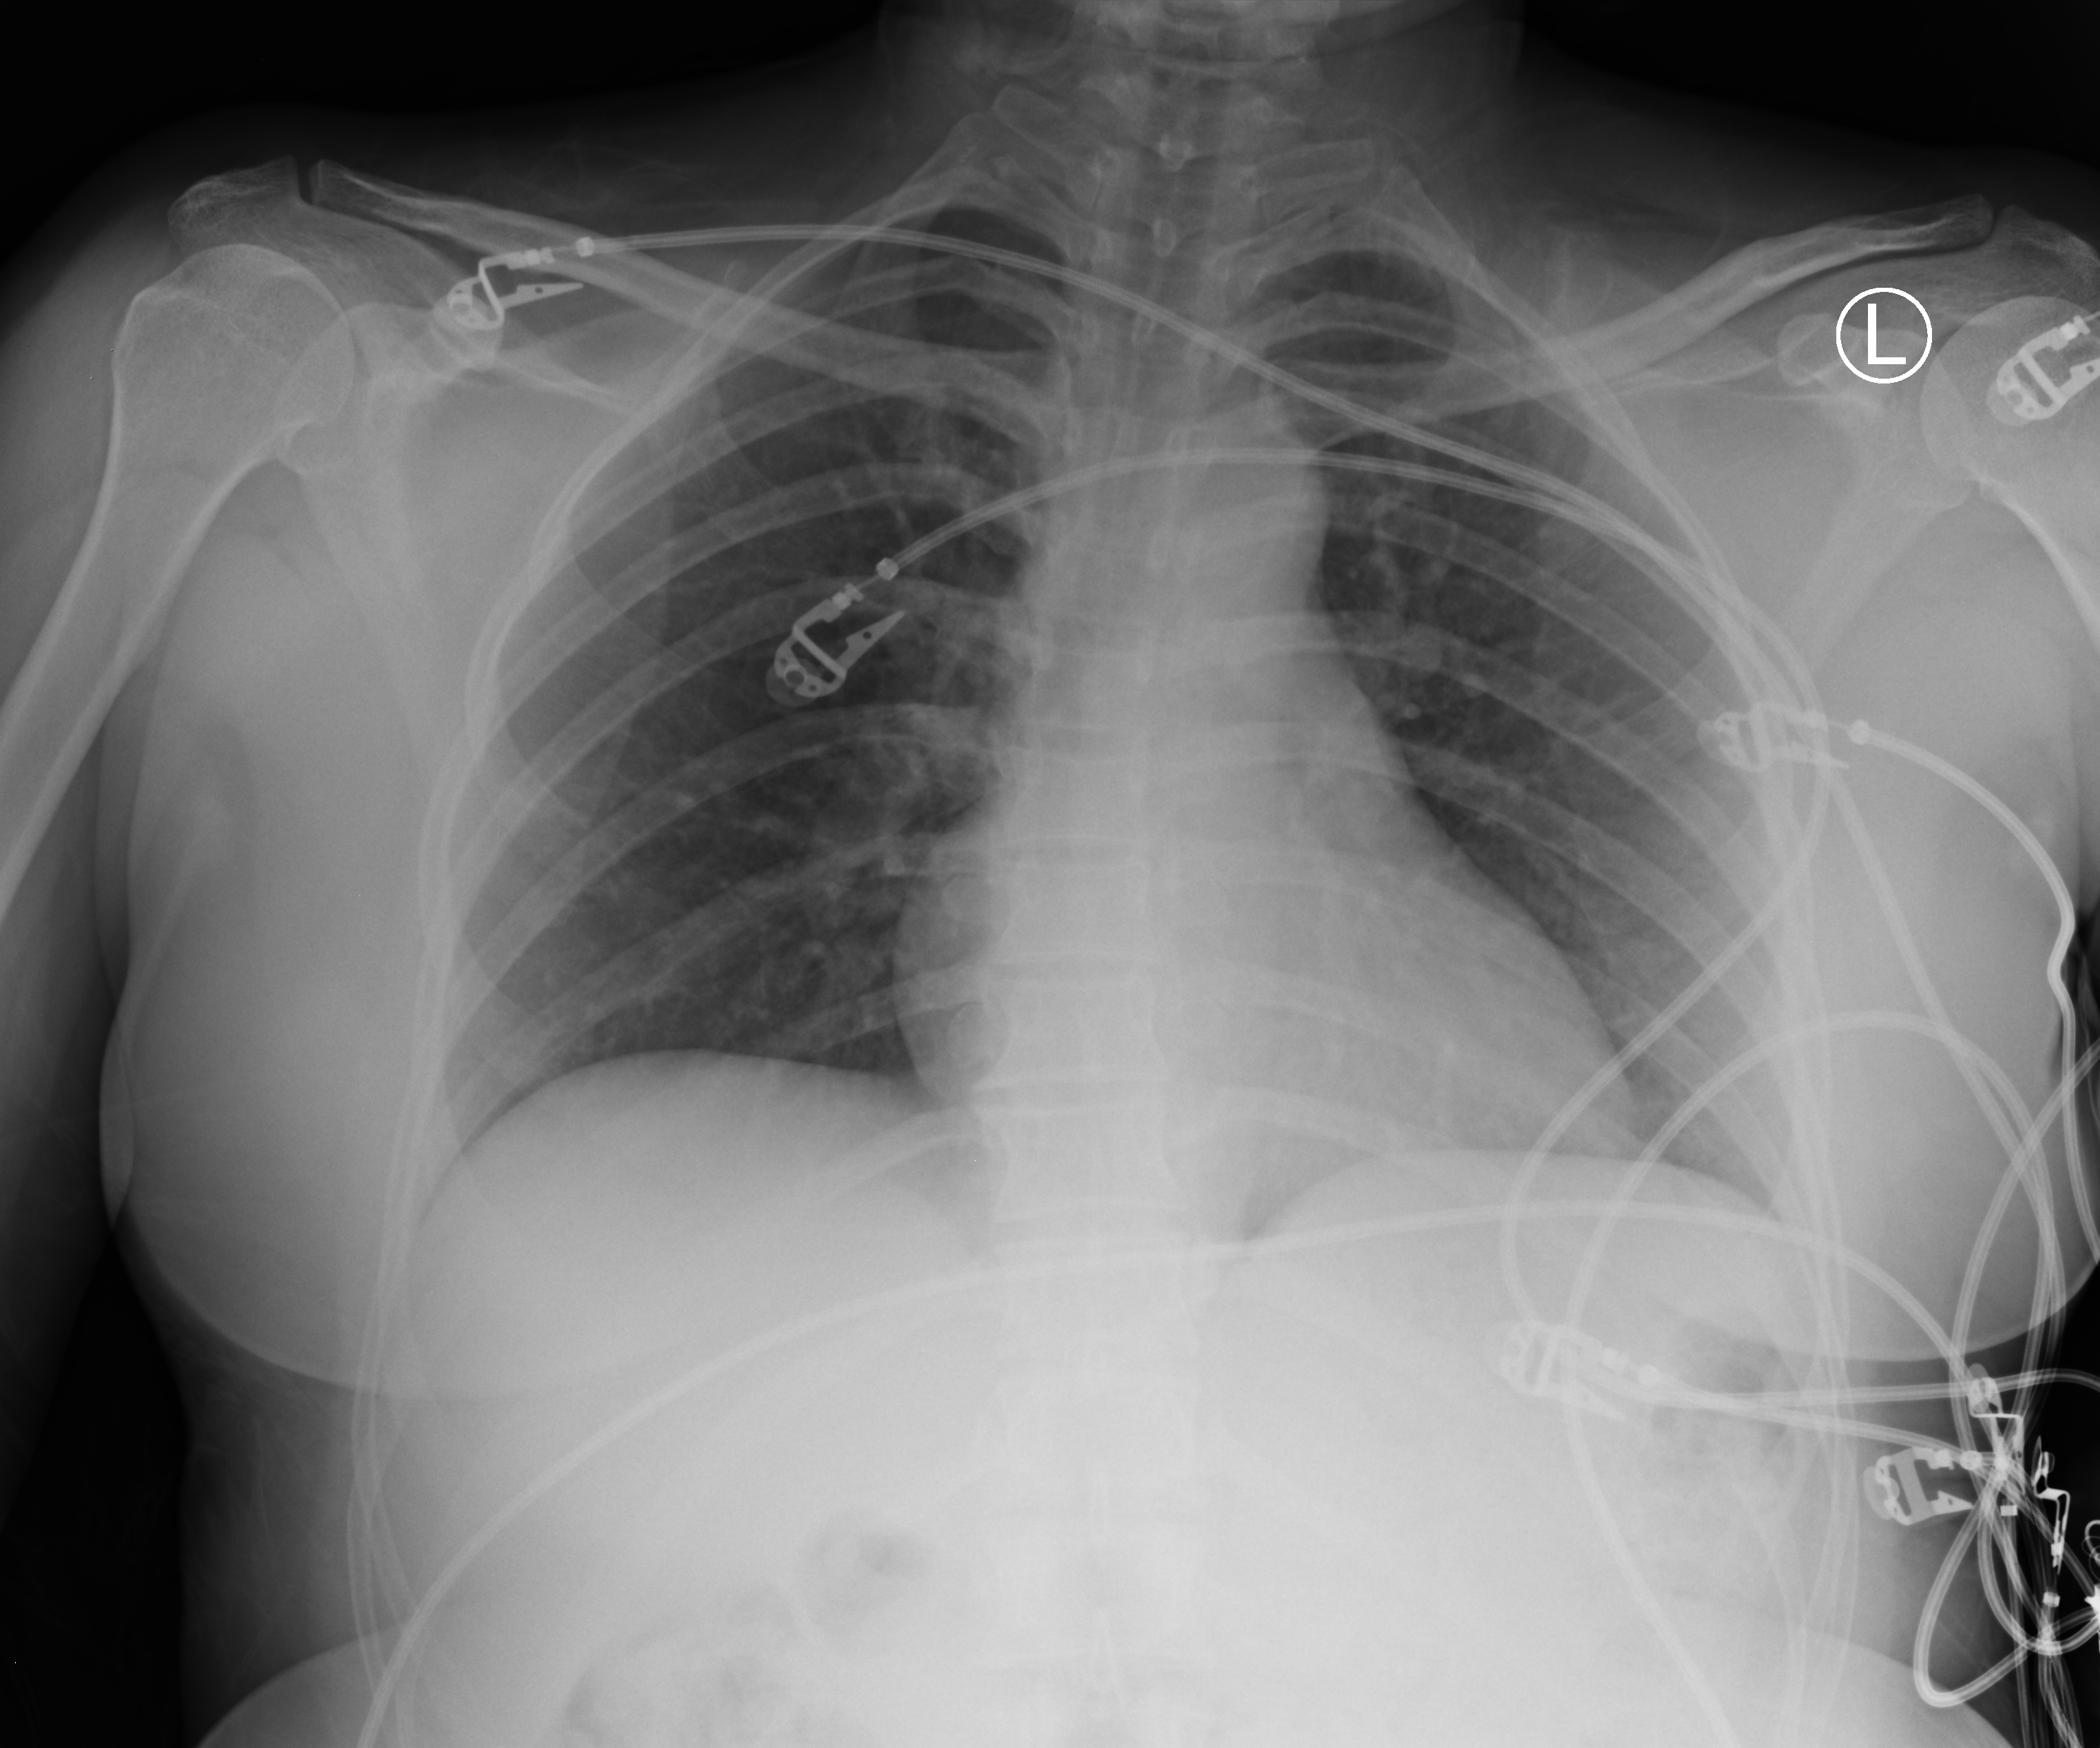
Frontal chest radiograph.
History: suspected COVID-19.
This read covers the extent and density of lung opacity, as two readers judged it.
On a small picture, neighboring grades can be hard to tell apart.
No ground-glass opacity or consolidation in either lung.